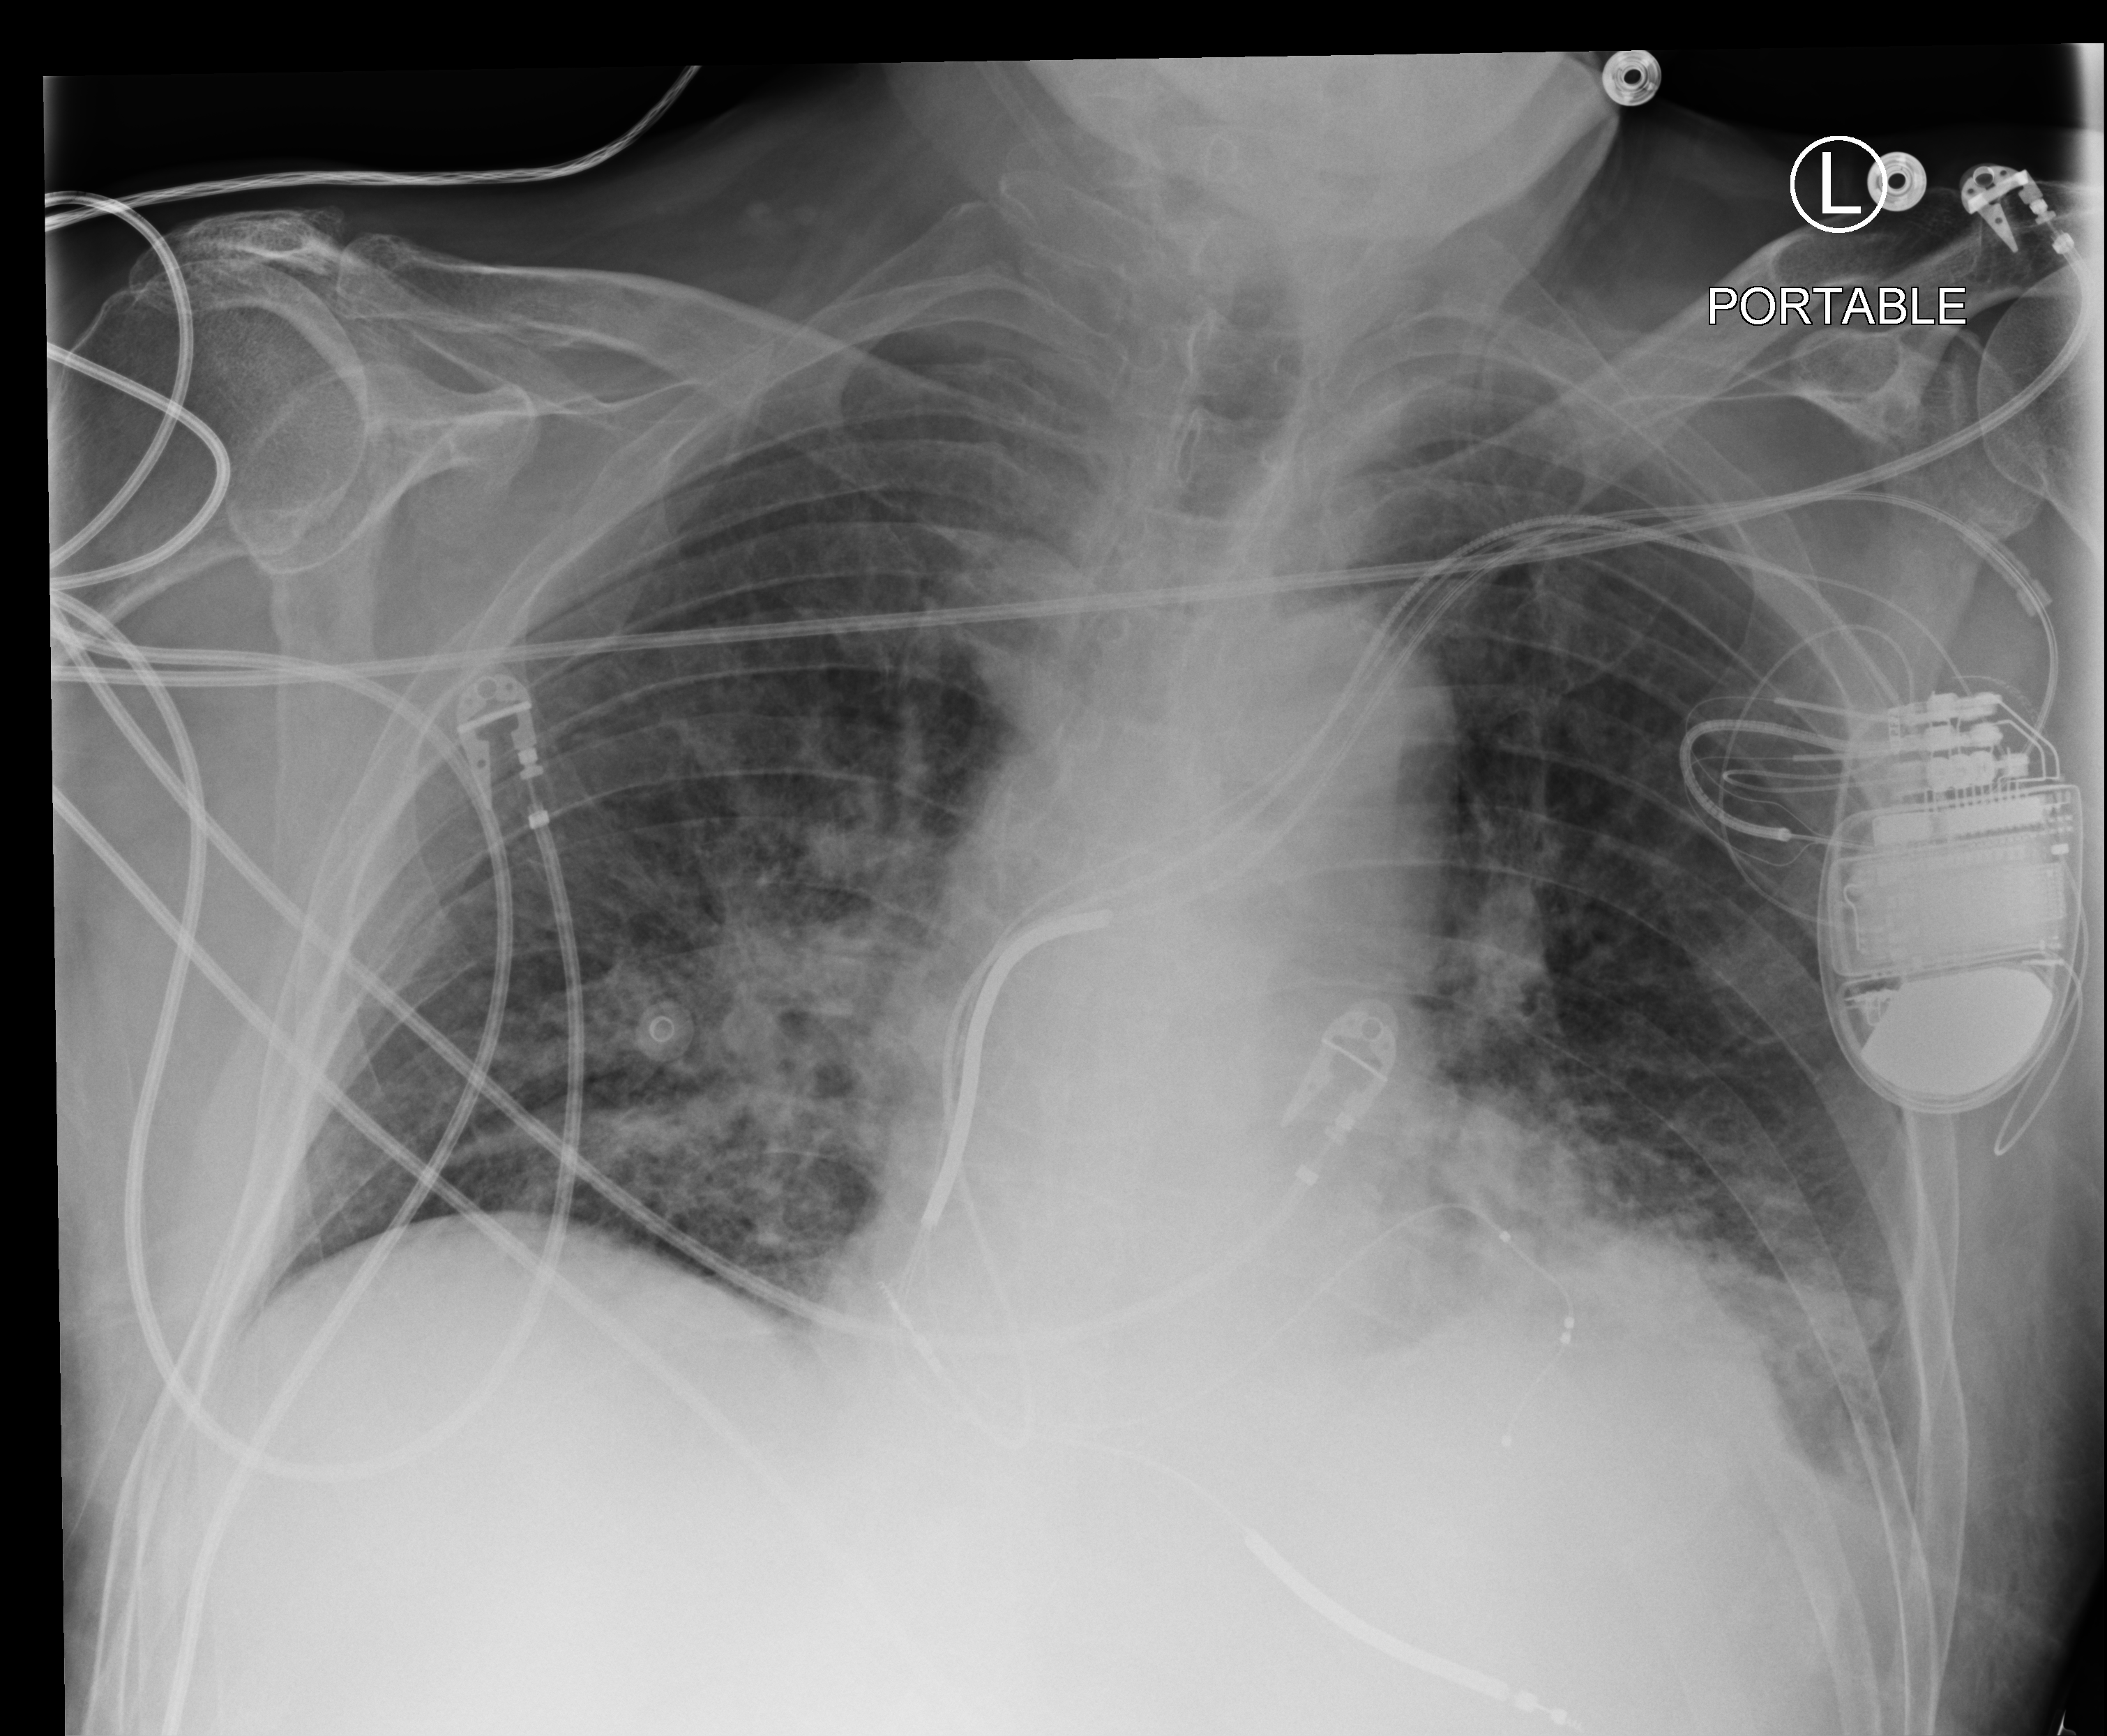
Frontal chest radiograph.
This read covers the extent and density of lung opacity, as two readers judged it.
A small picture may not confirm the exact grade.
Right lung: one reader saw ground-glass opacity, involving 25–50%; the other saw mixed opacity, mostly ground-glass, involving 25–50%. Left lung: mixed opacity, mostly ground-glass, involving up to 50% (readers differ).